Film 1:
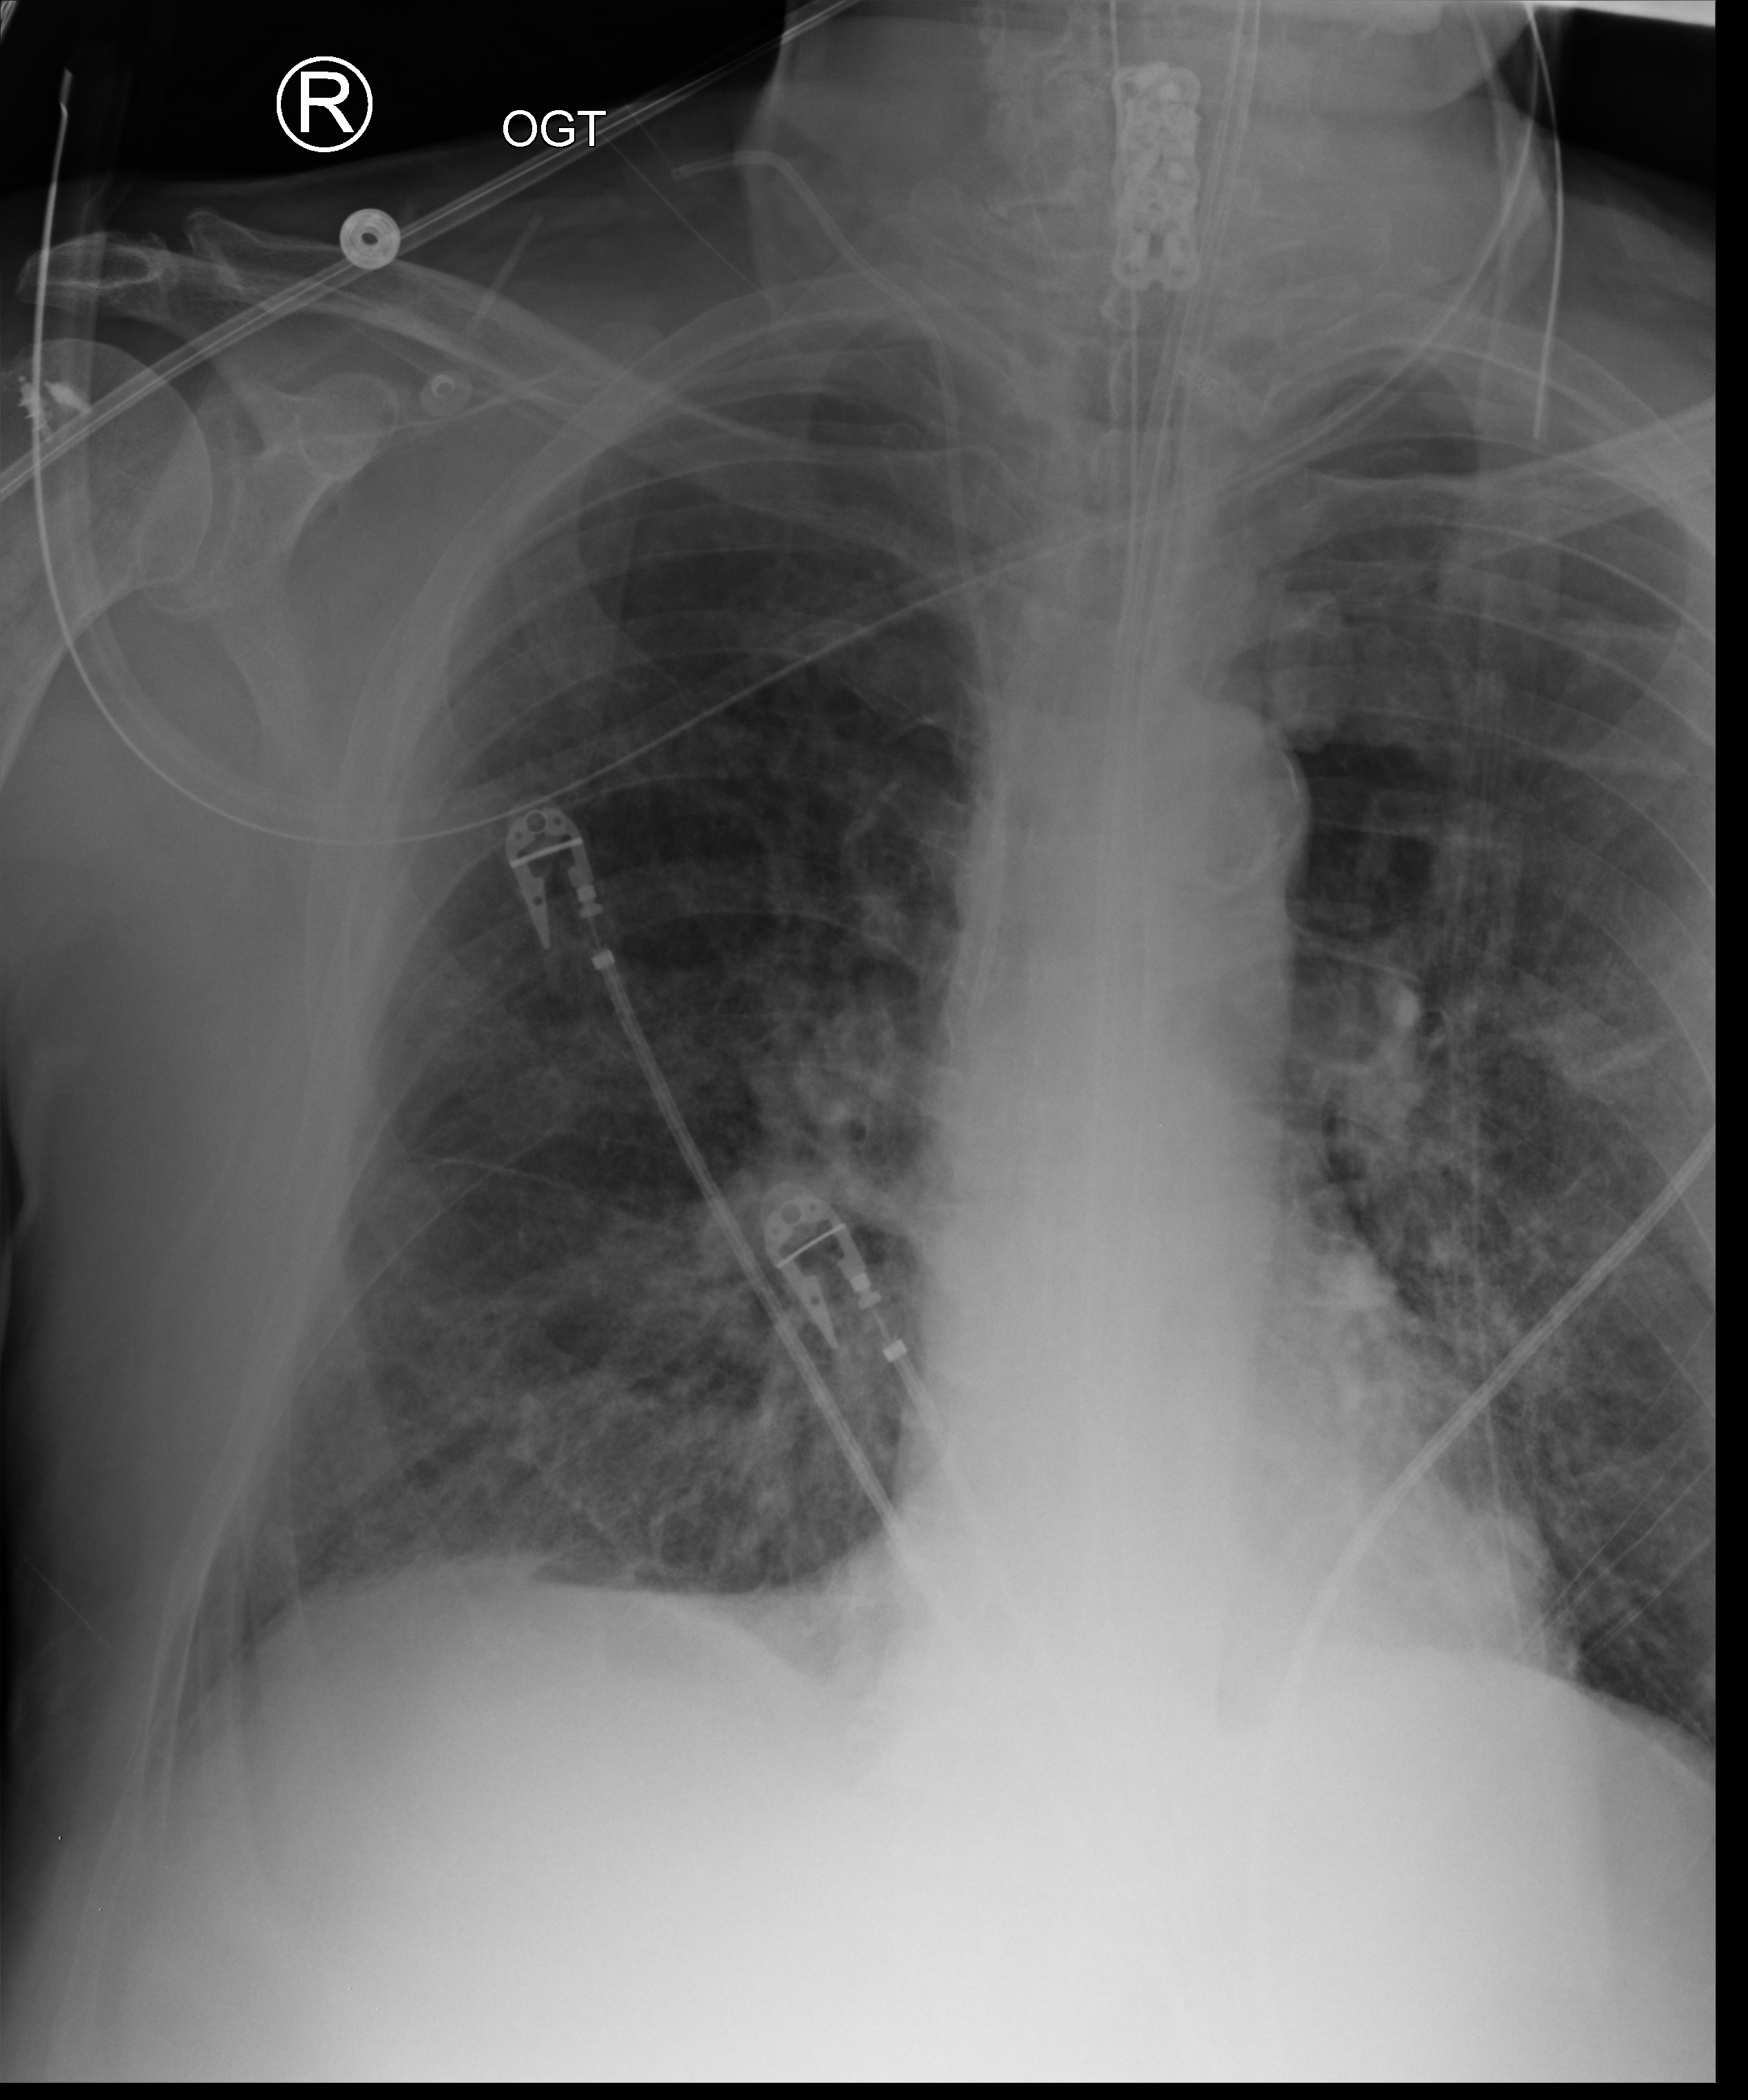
Chest X-ray, frontal view.
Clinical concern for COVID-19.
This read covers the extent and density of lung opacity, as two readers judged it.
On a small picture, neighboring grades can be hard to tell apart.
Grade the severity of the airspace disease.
Right lung: ground-glass opacity, involving 25–50%. Left lung: ground-glass opacity, involving 25–50%.
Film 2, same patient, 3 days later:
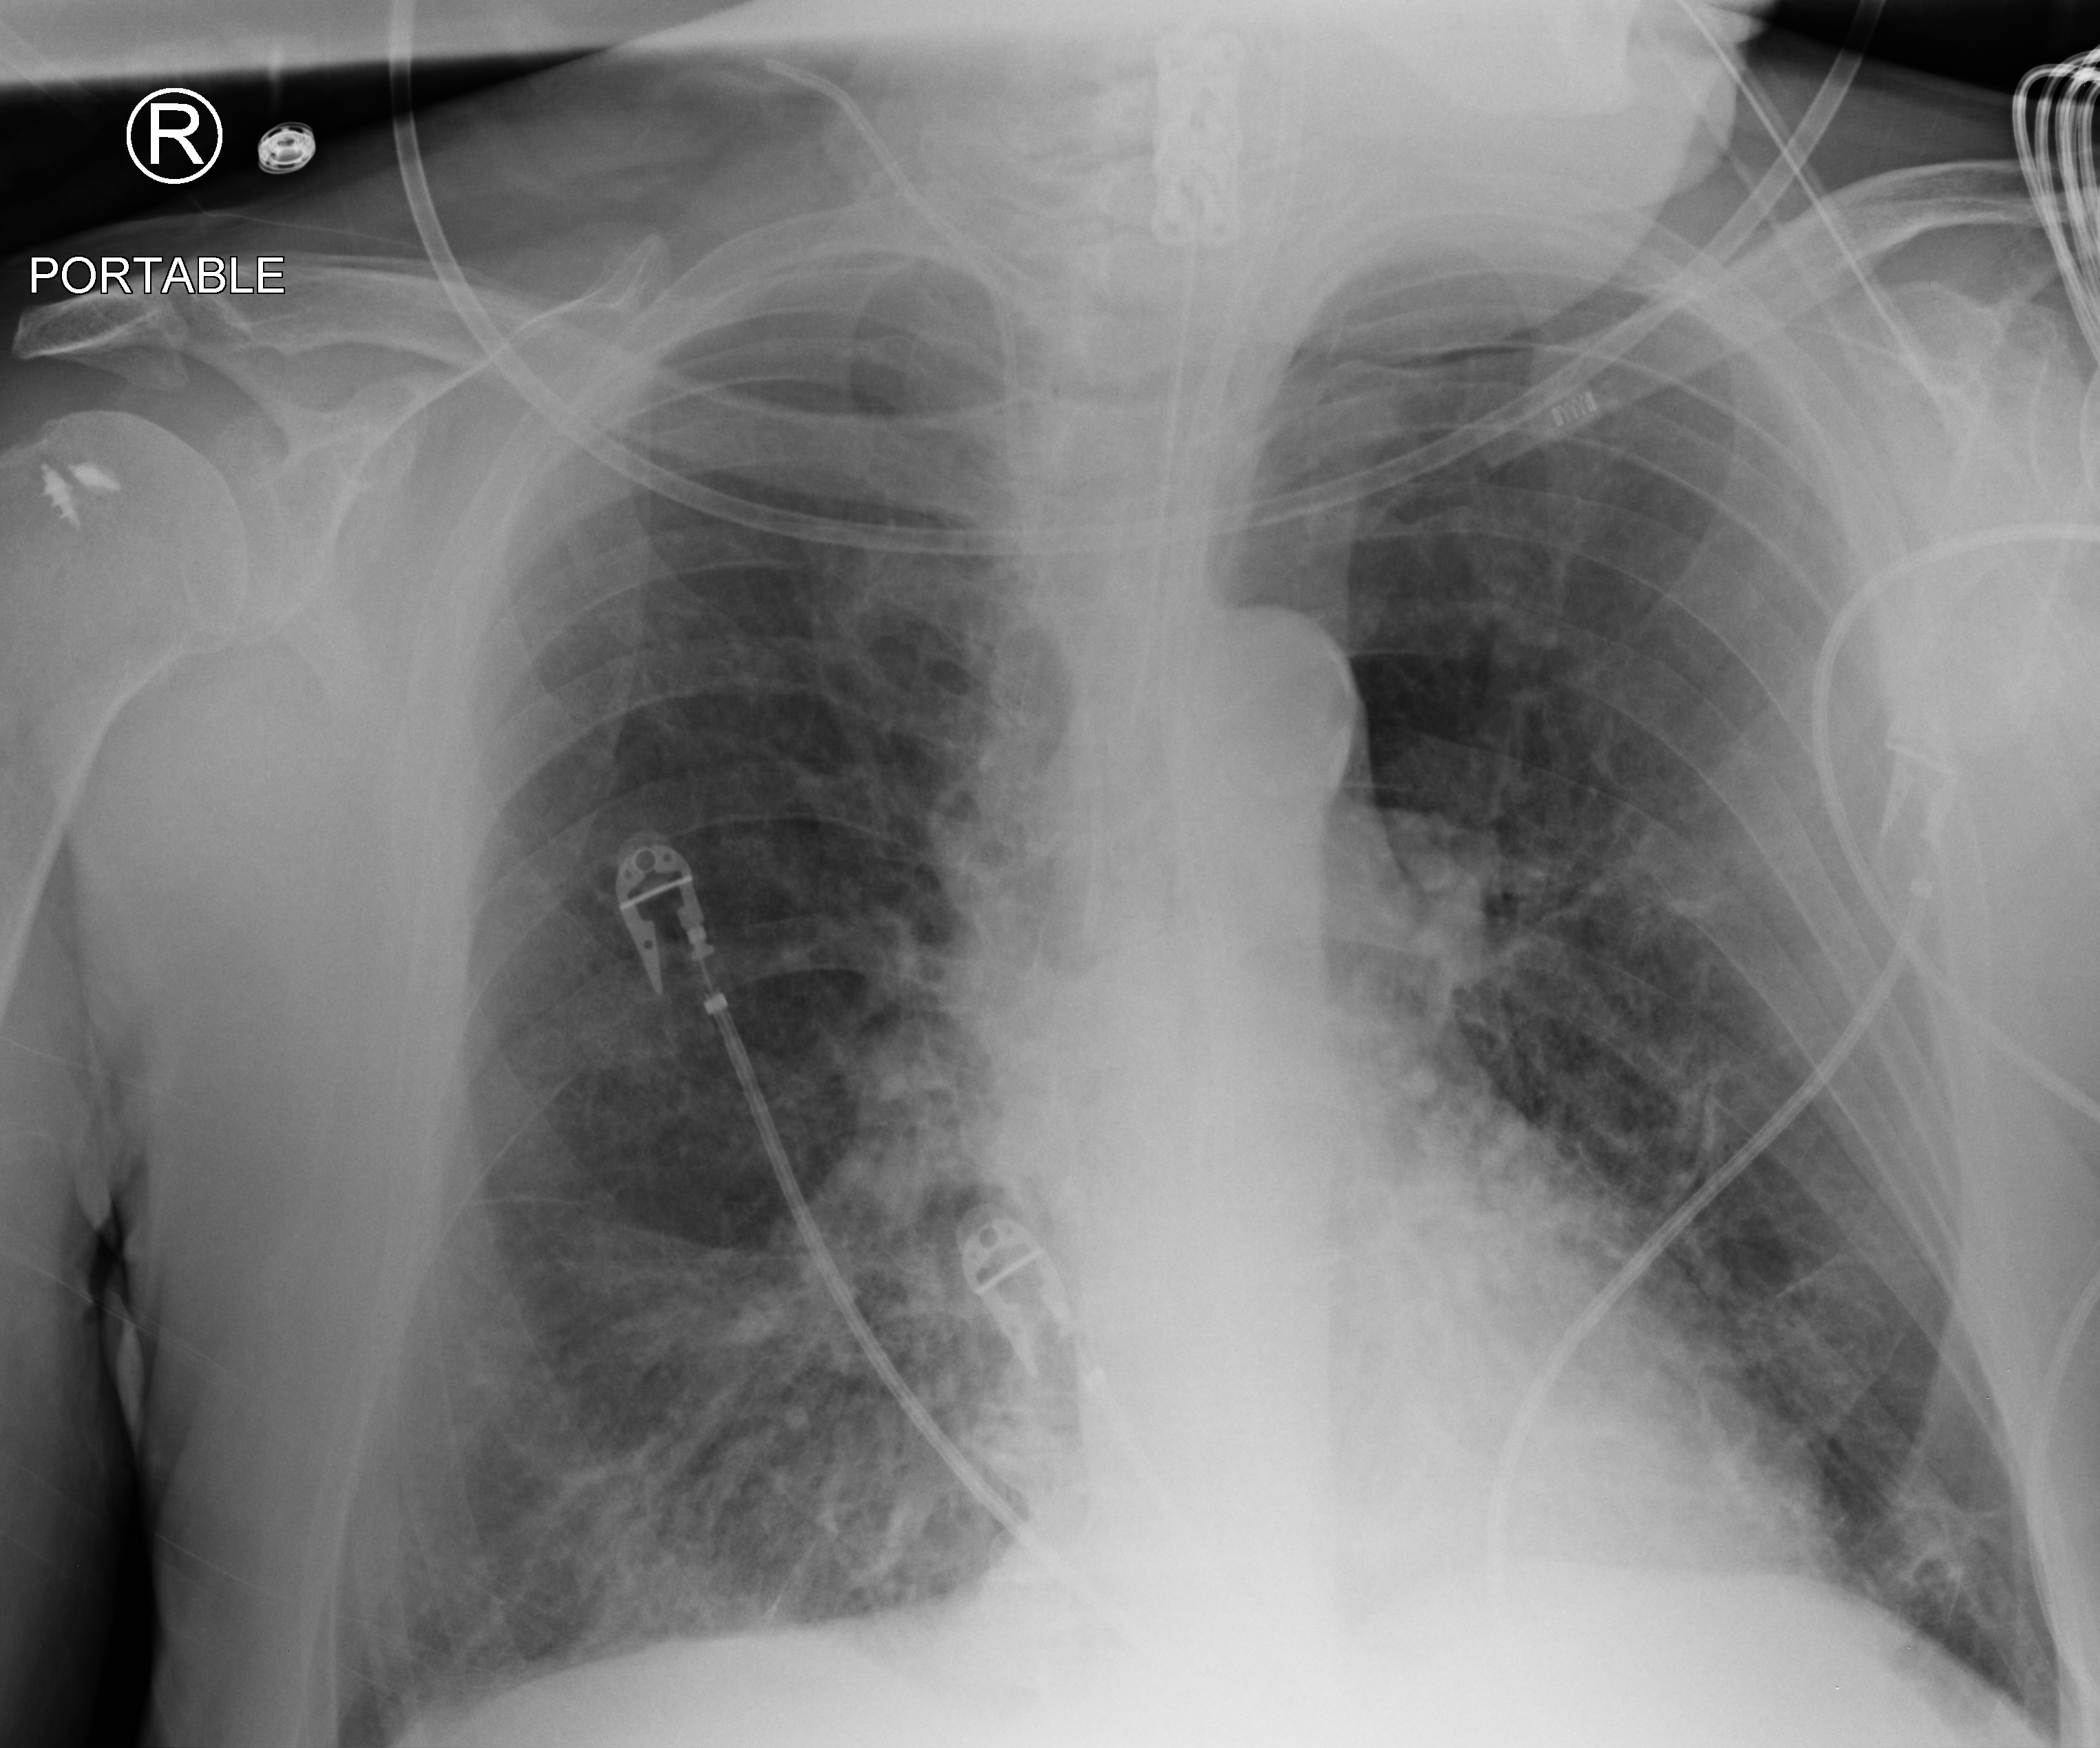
Right lung: ground-glass opacity, involving 25–50%. Left lung: ground-glass opacity, involving 25–50%.
Note: left lung not entirely included.
The first and last films have the same mean total extent, 4 of 8.